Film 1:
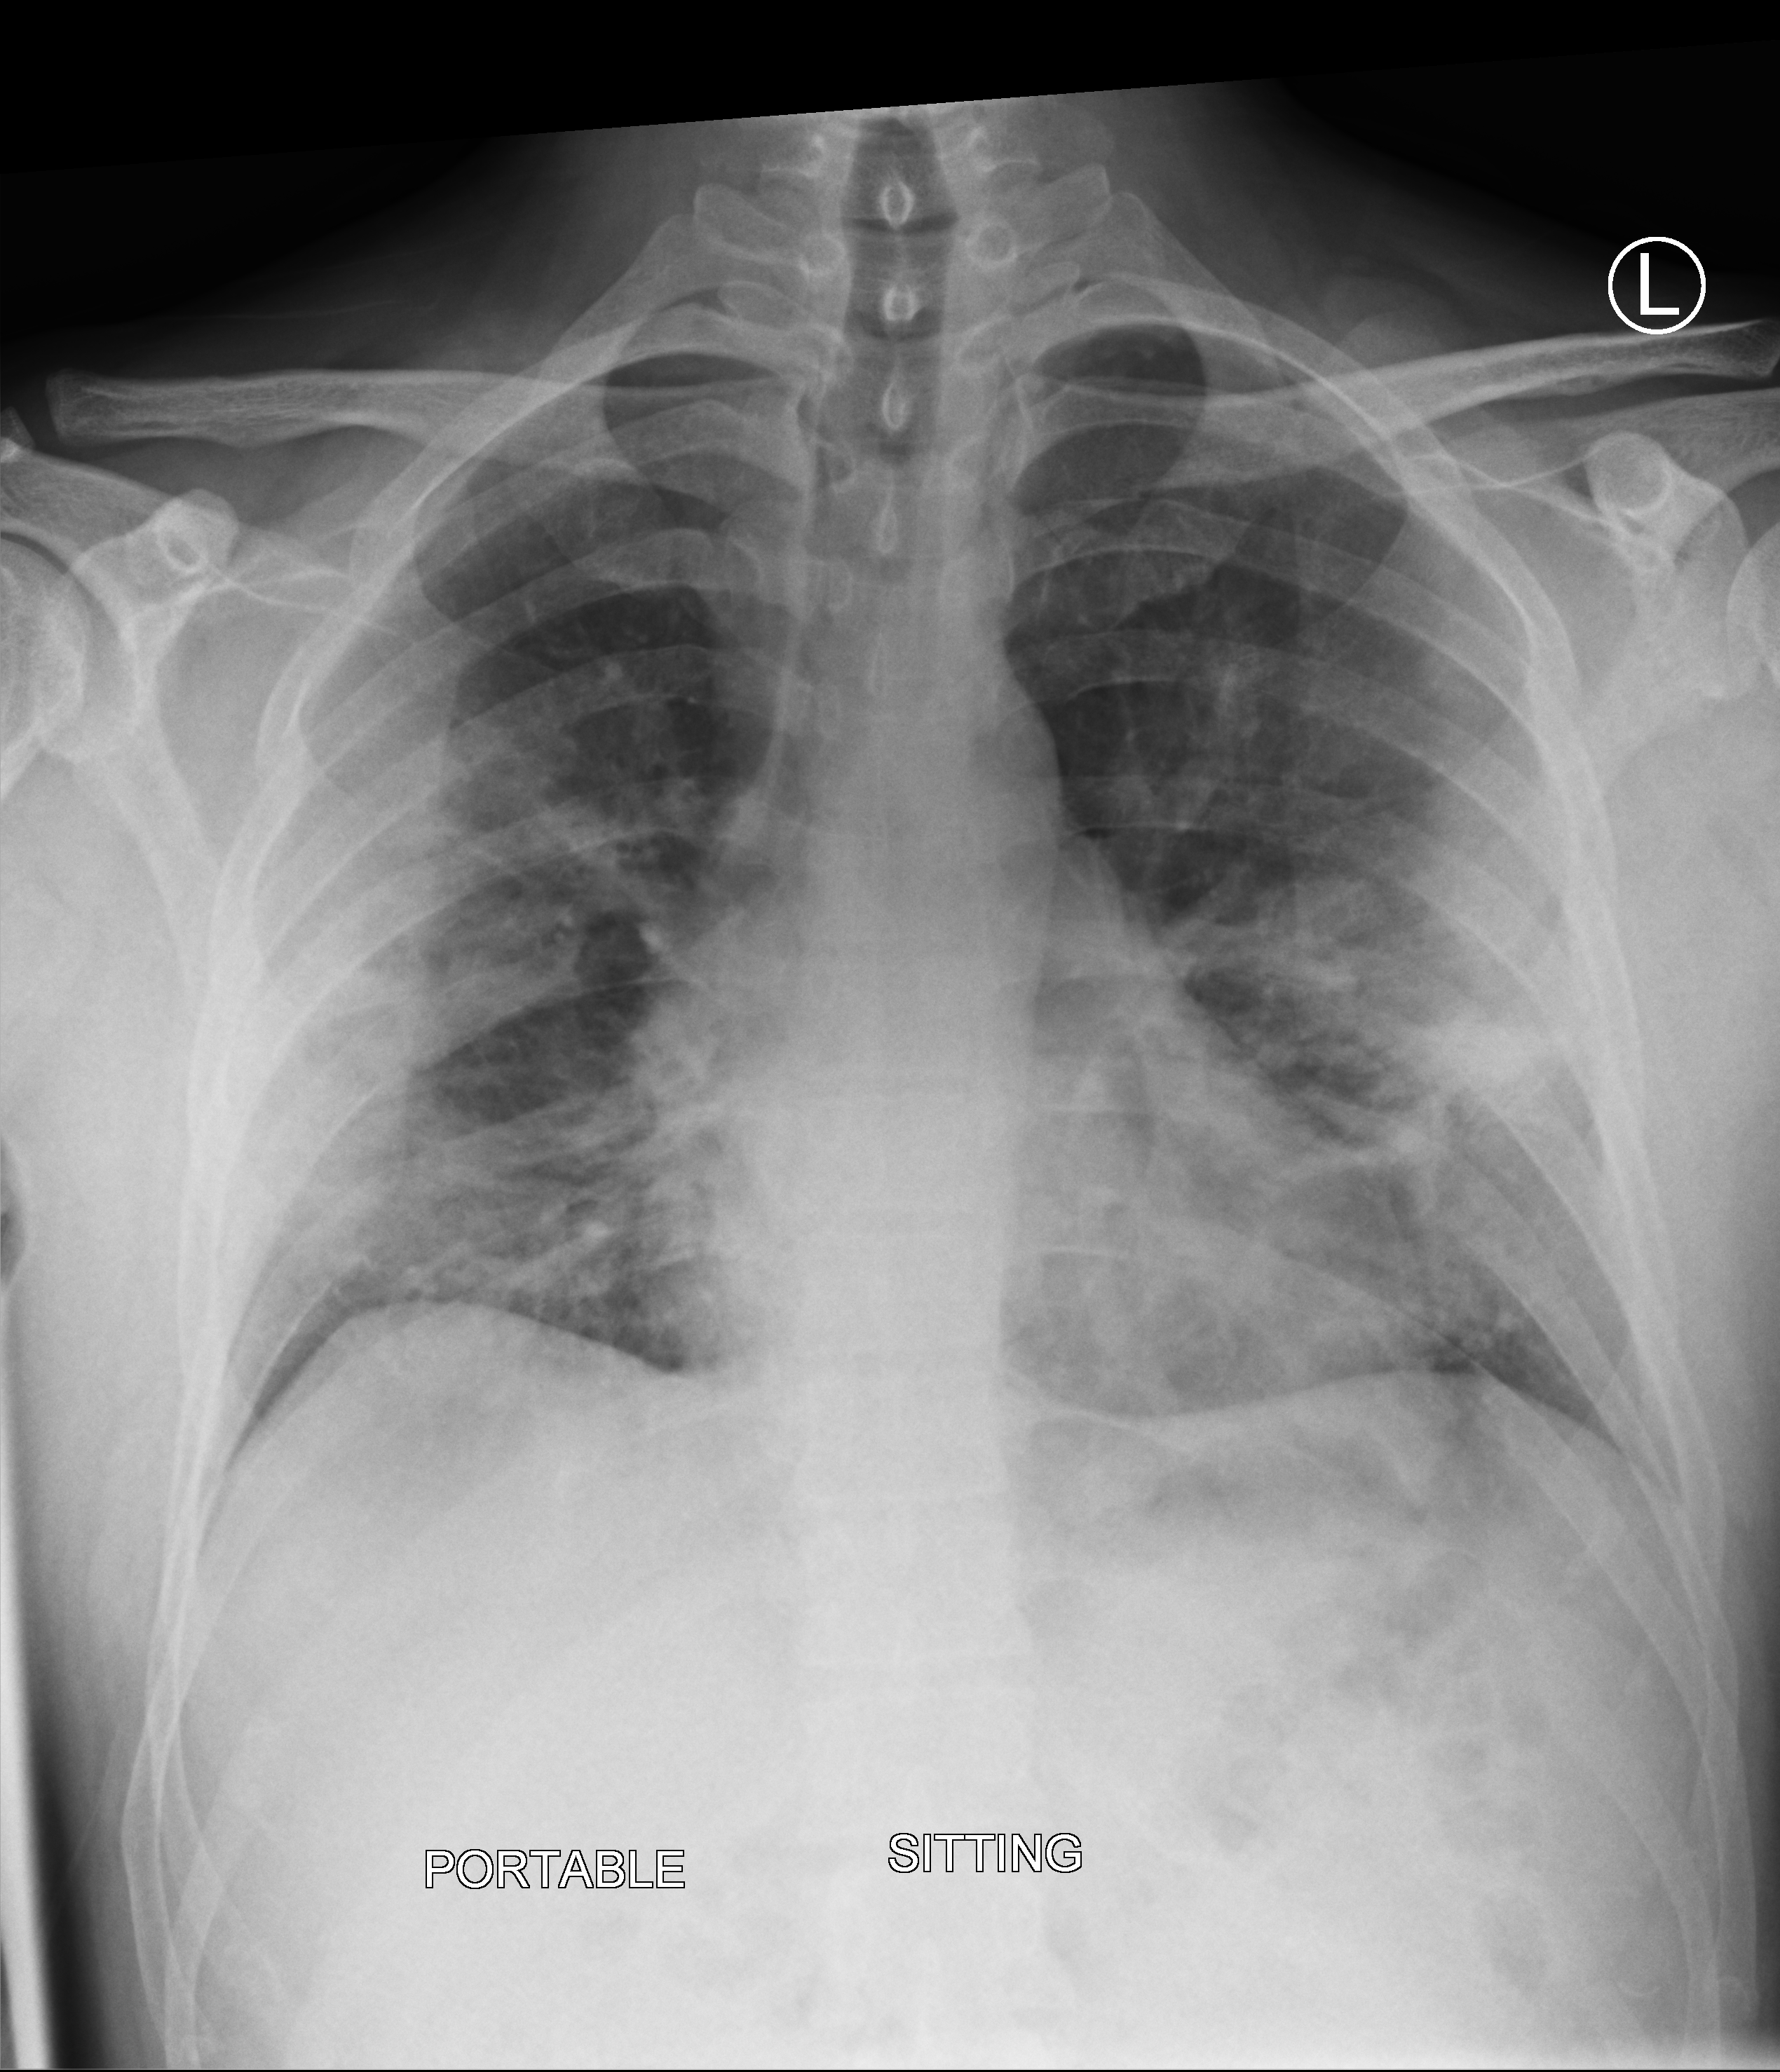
Frontal chest film.
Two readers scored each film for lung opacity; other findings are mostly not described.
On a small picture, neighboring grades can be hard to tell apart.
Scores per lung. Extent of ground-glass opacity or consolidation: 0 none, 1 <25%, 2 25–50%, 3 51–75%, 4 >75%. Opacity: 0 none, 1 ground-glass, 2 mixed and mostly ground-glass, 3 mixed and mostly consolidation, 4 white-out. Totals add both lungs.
Reader 1: extent right 3, left 3 (total 6); opacity right 3, left 3 (total 6).
Reader 2: extent right 3, left 3 (total 6); opacity right 2, left 2 (total 4).
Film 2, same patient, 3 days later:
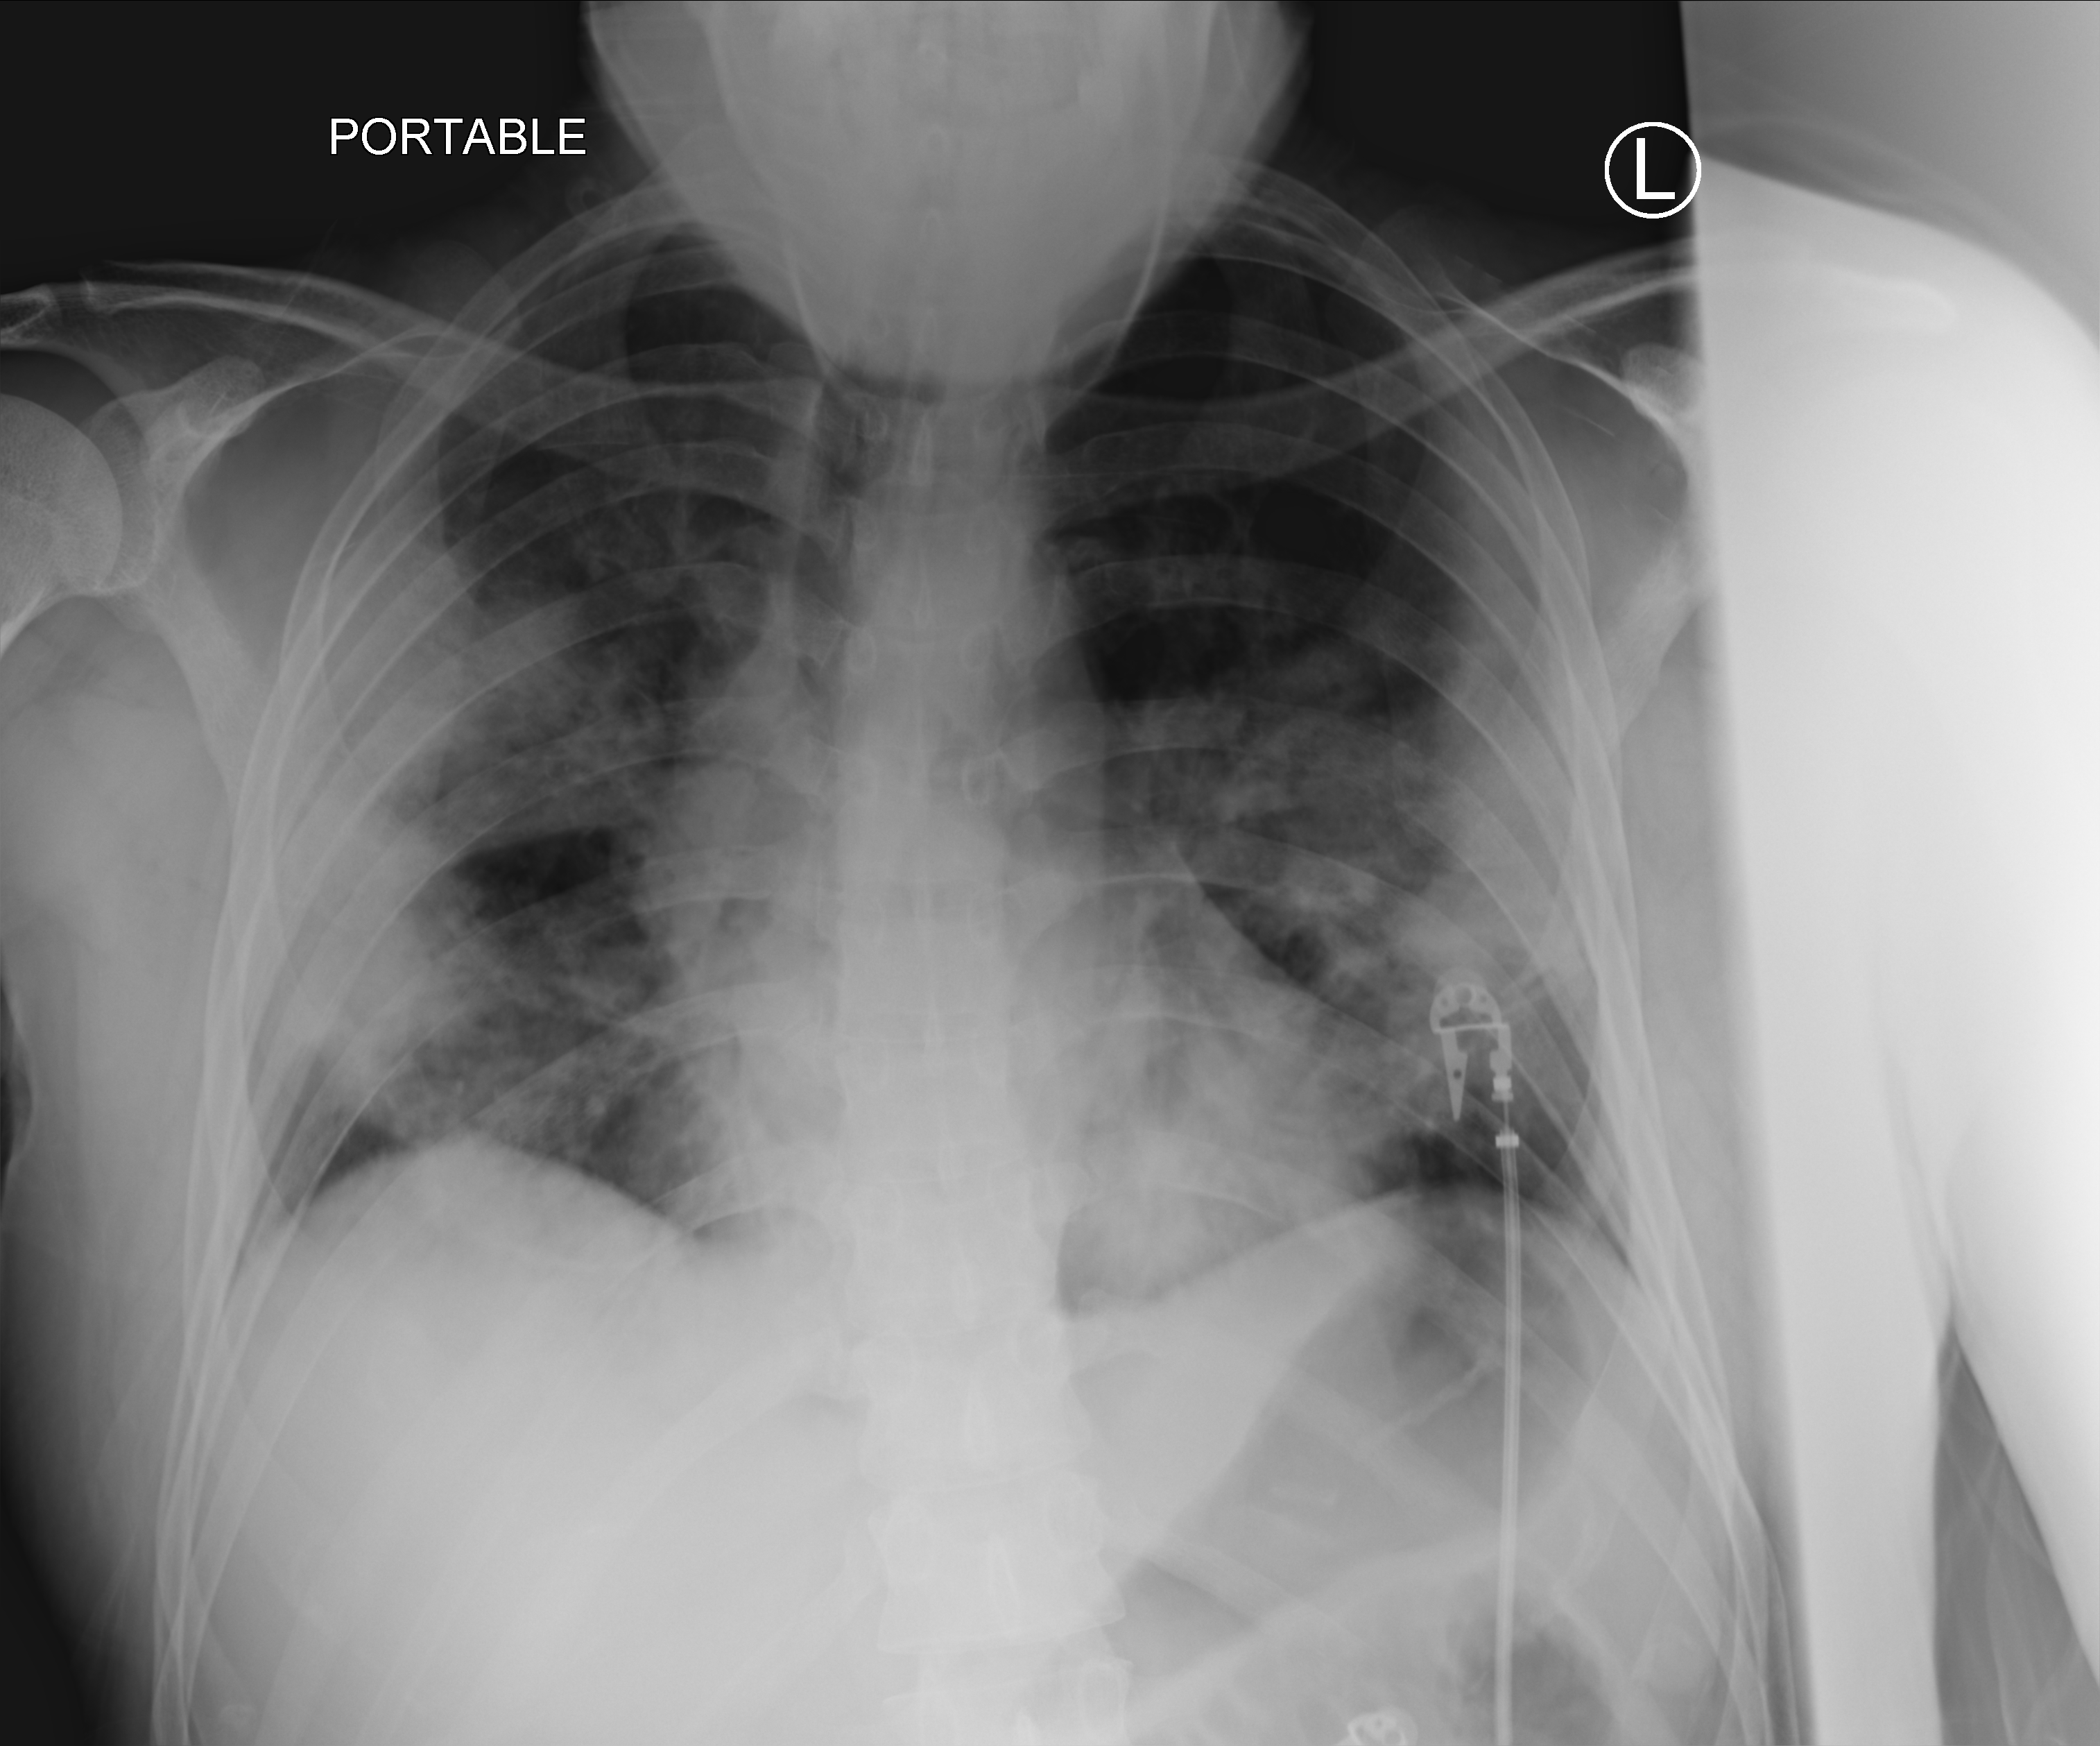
Reader 1: extent right 3, left 3 (total 6); opacity right 3, left 3 (total 6).
Reader 2: extent right 3, left 3 (total 6); opacity right 3, left 3 (total 6).
The first and last films have the same mean total extent, 6 of 8.